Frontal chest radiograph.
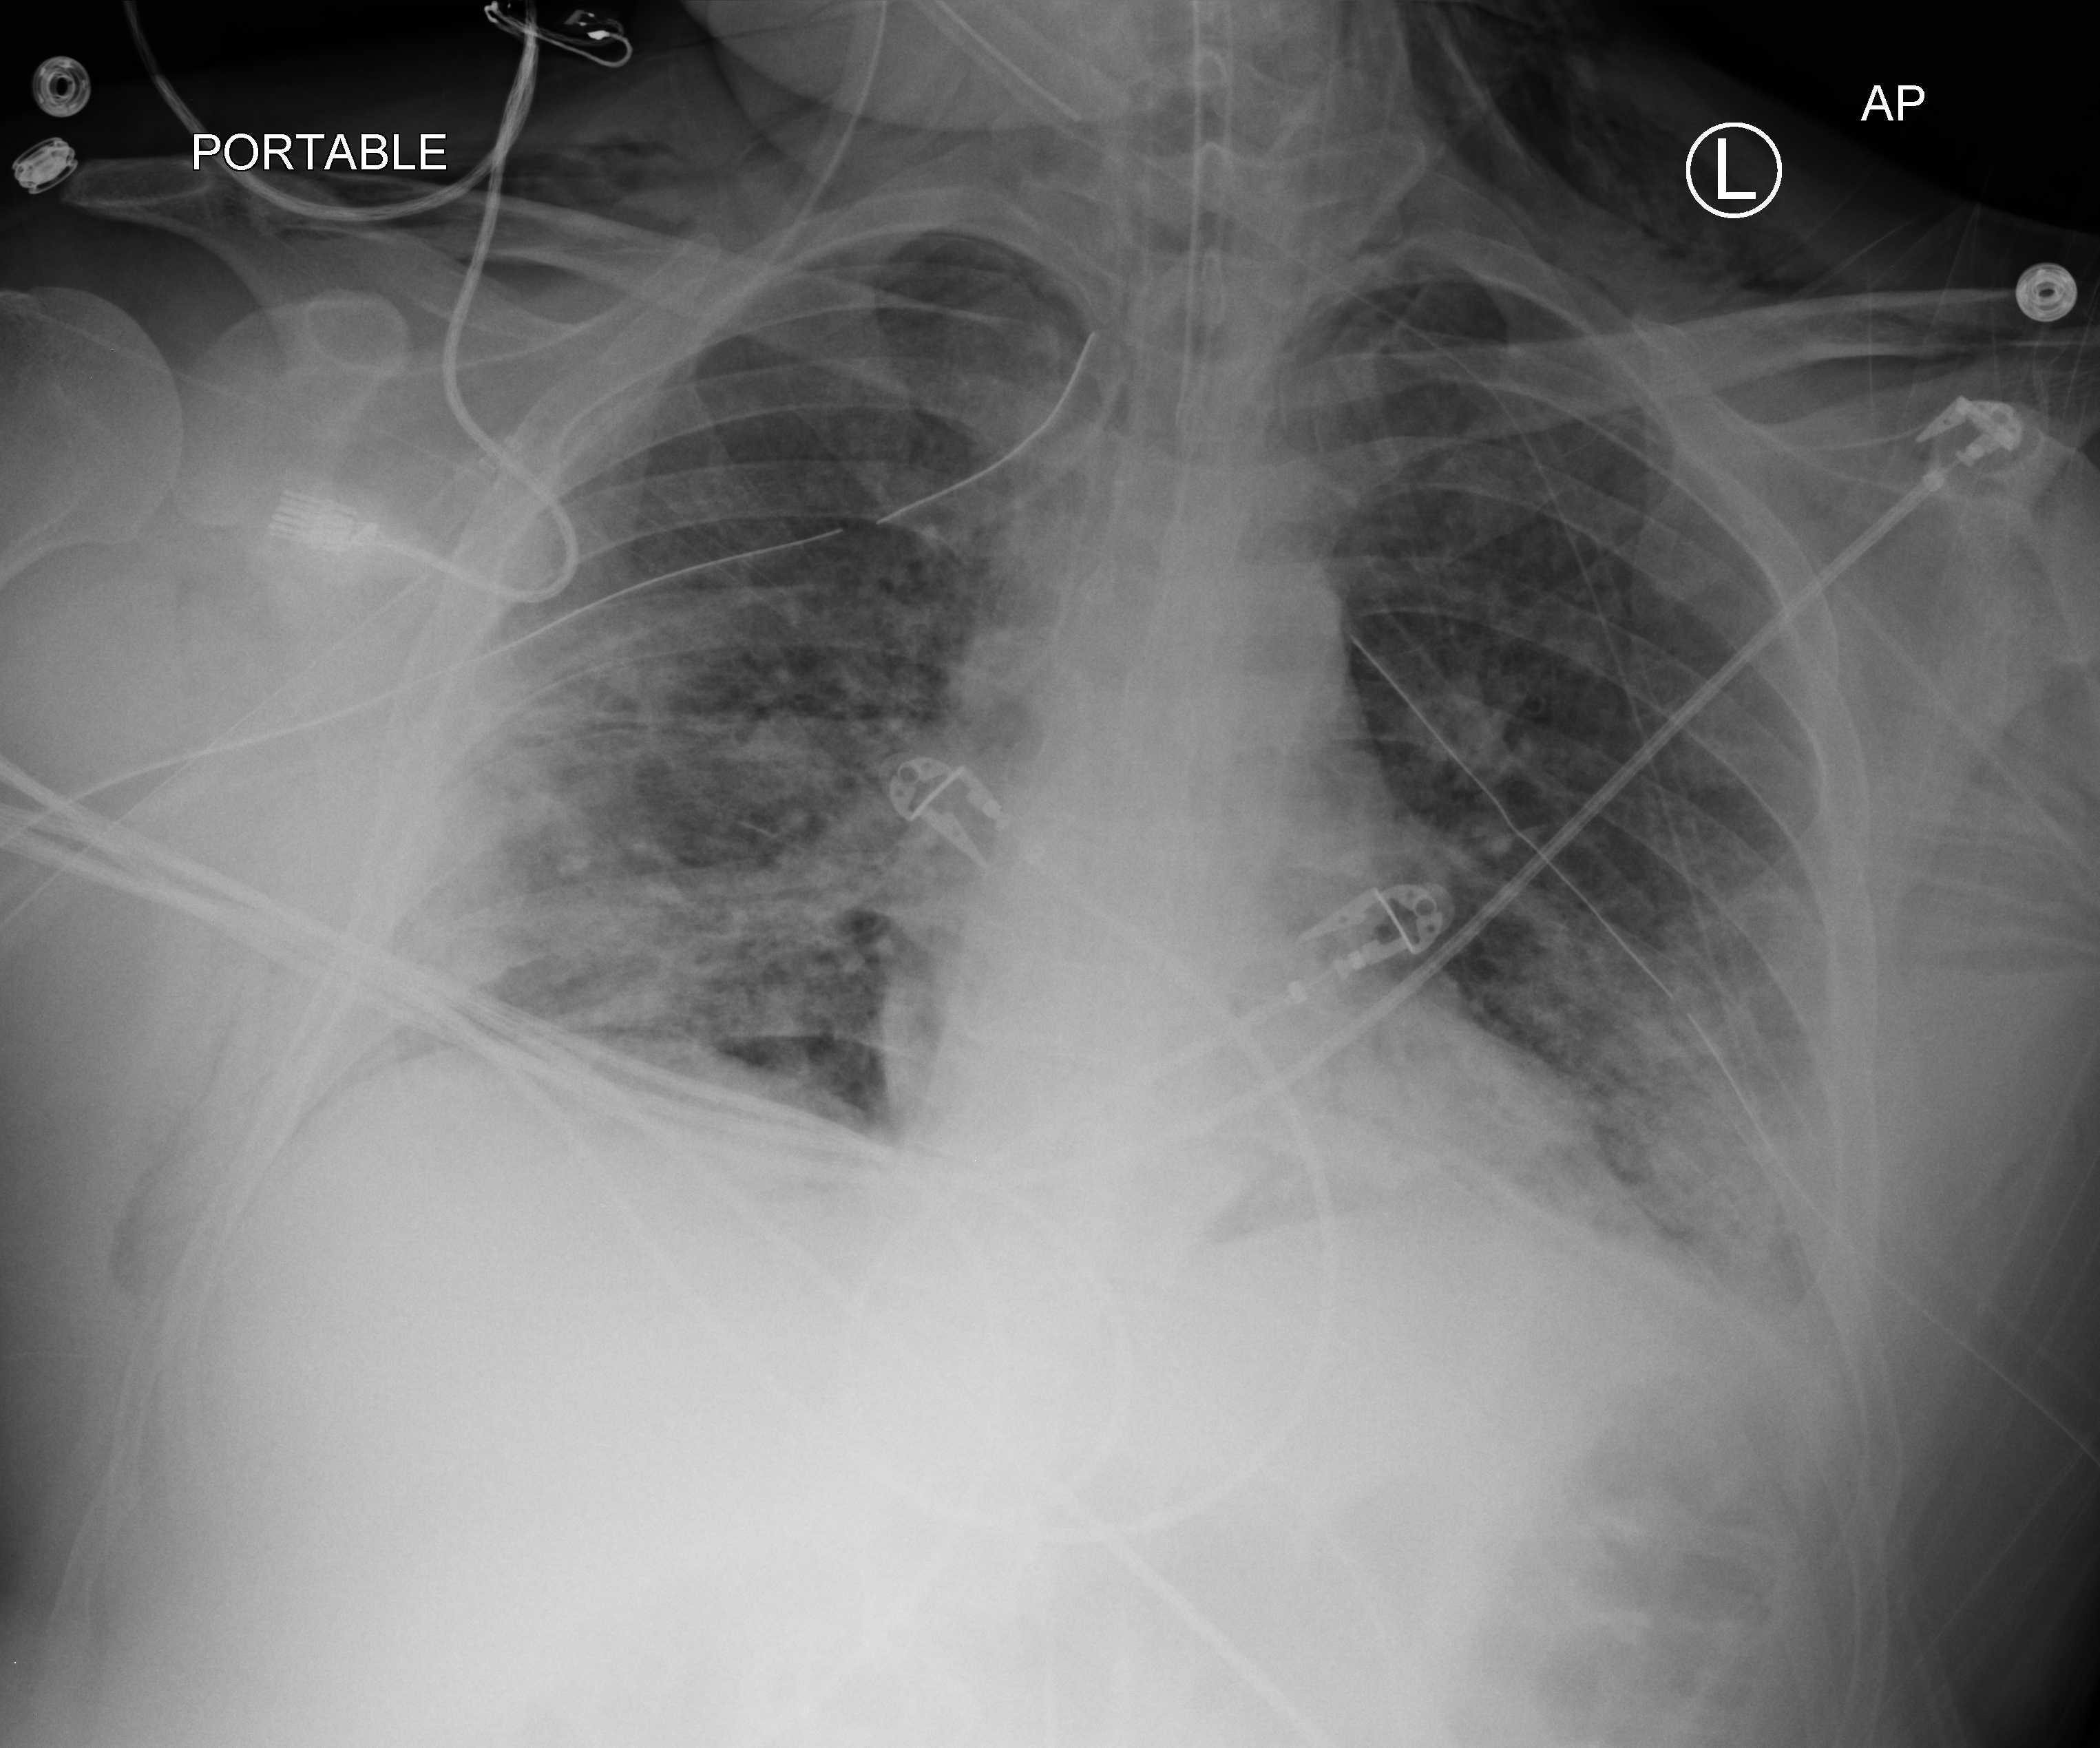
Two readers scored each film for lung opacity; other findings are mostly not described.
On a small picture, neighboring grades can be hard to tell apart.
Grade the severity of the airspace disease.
Right lung: one reader saw mixed opacity, mostly consolidation, involving 51–75%; the other saw mixed opacity, mostly ground-glass, involving 51–75%. Left lung: one reader saw mixed opacity, mostly consolidation, involving 25–50%; the other saw mixed opacity, mostly ground-glass, involving 51–75%.